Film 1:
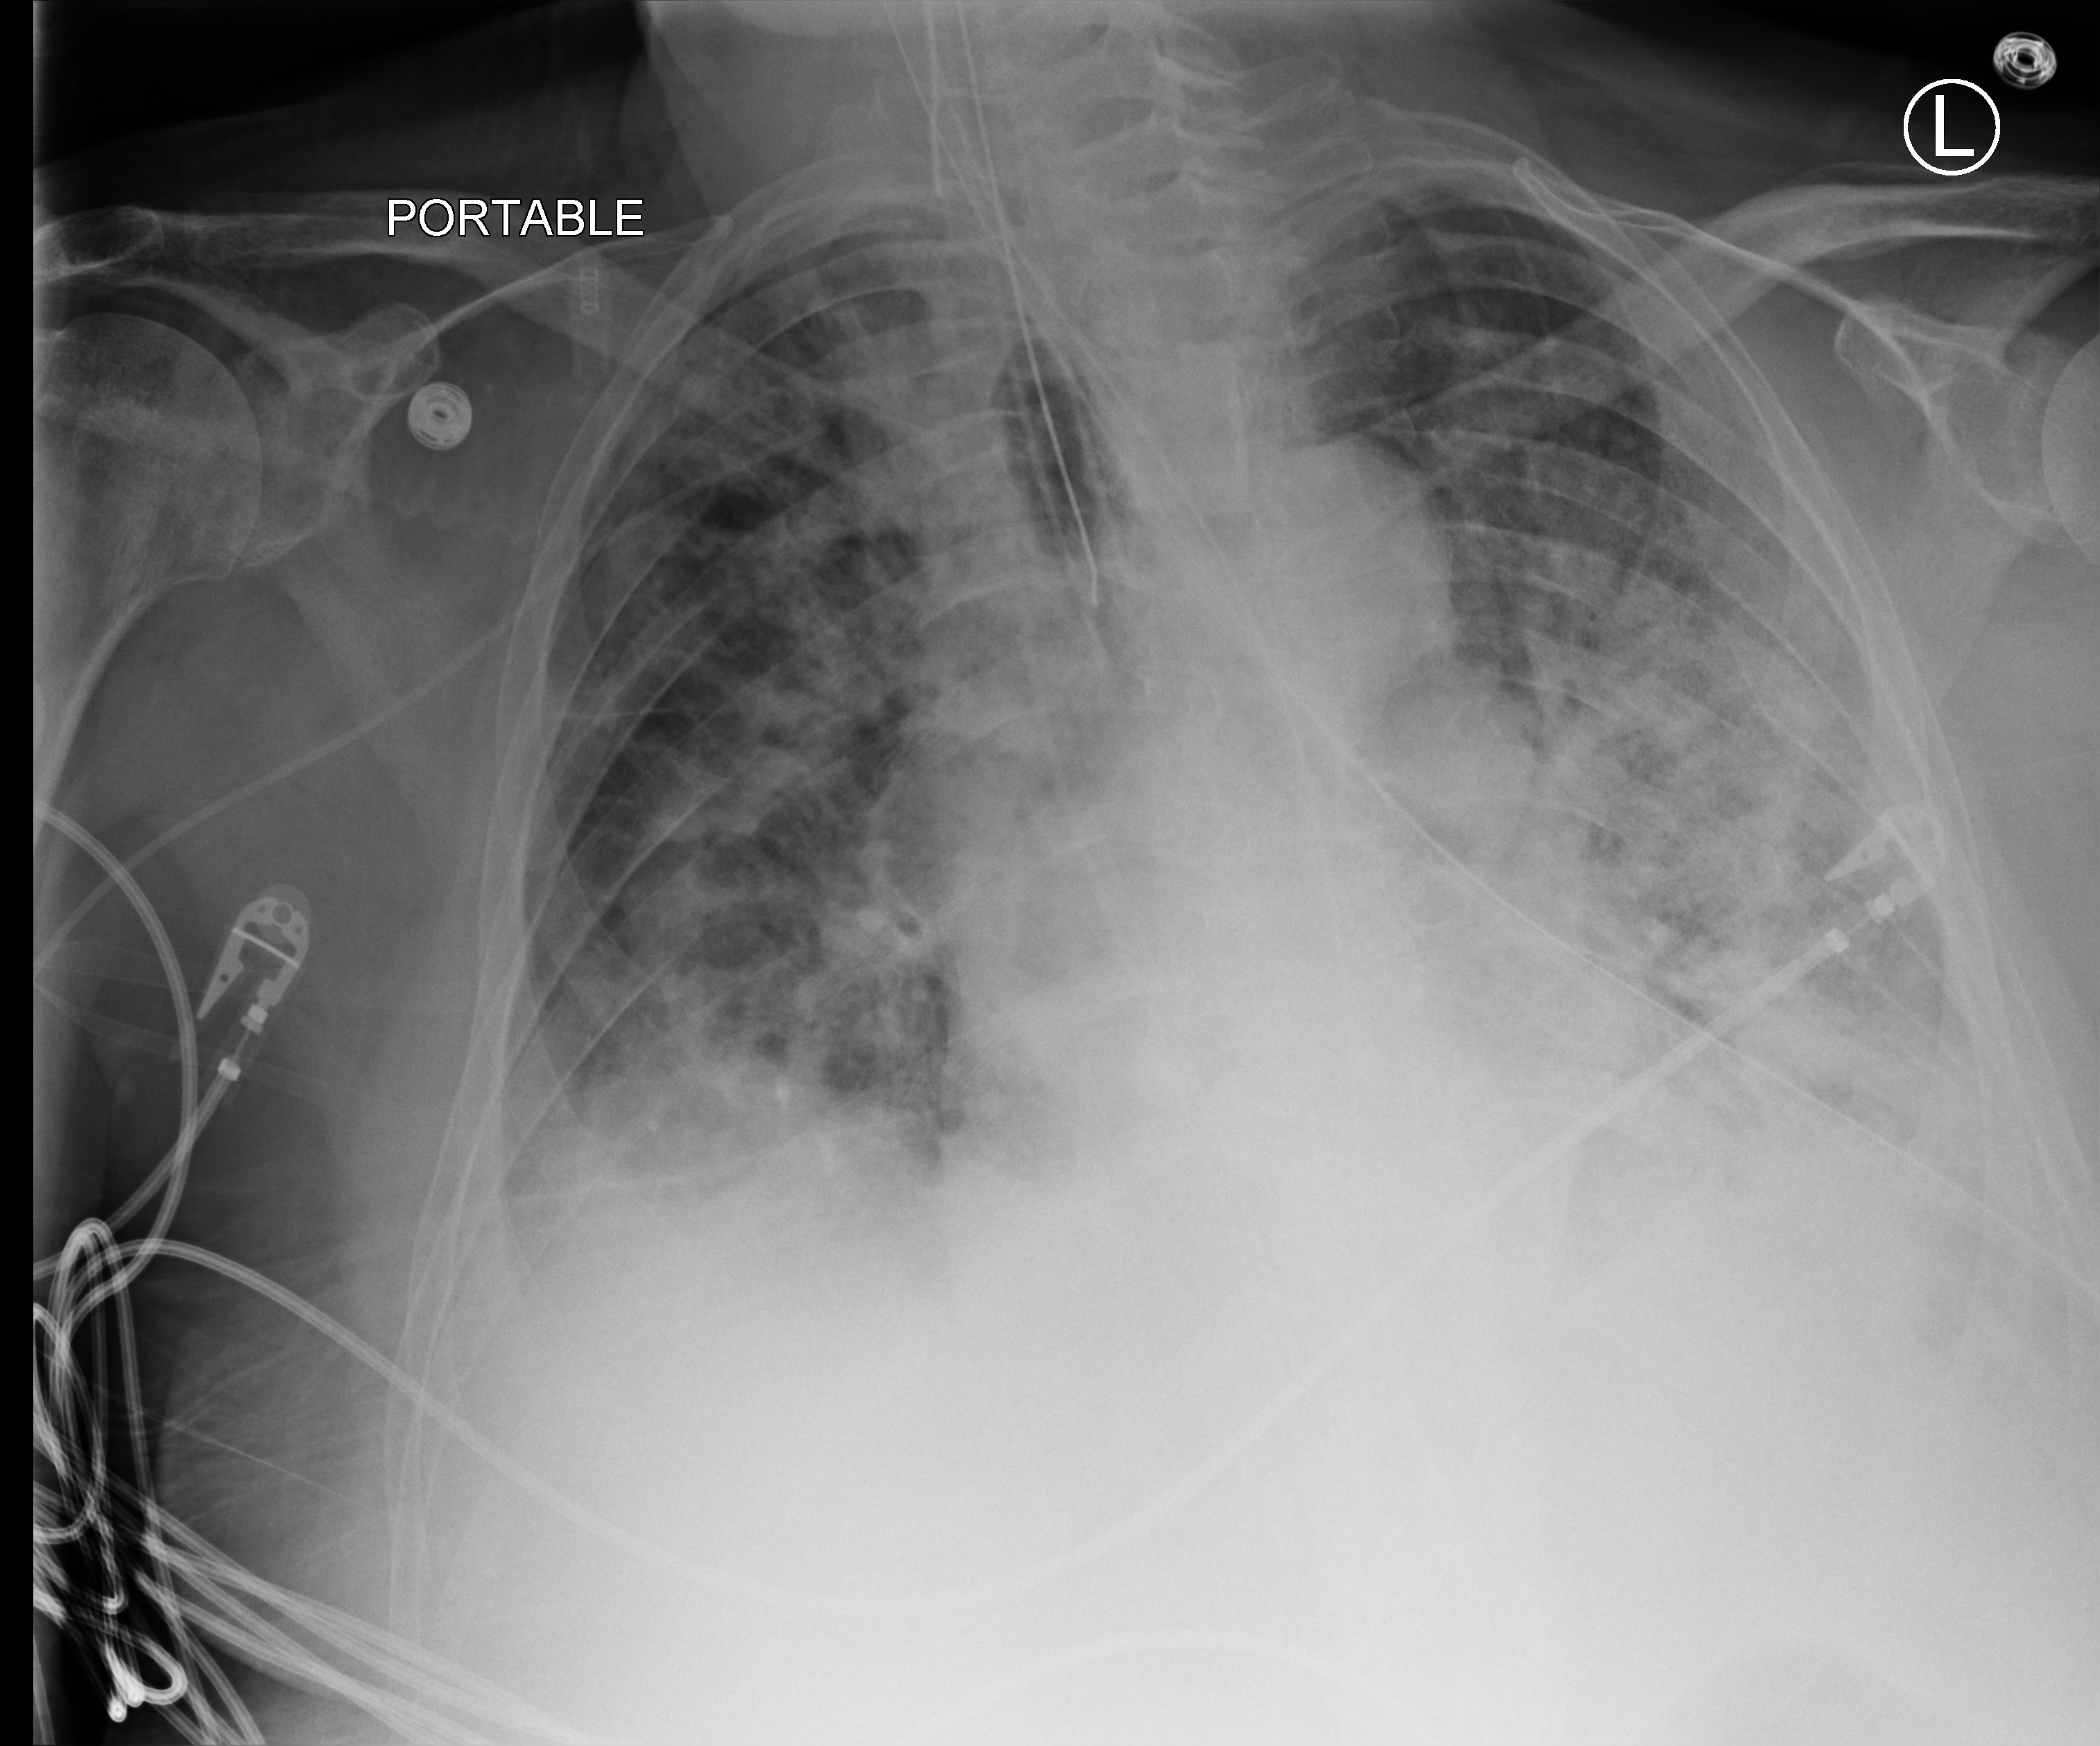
Frontal chest radiograph.
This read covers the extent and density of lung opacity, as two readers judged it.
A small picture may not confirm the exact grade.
Right lung: mixed opacity, mostly consolidation, involving over 75%. Left lung: mixed opacity, mostly consolidation, involving over 75%.
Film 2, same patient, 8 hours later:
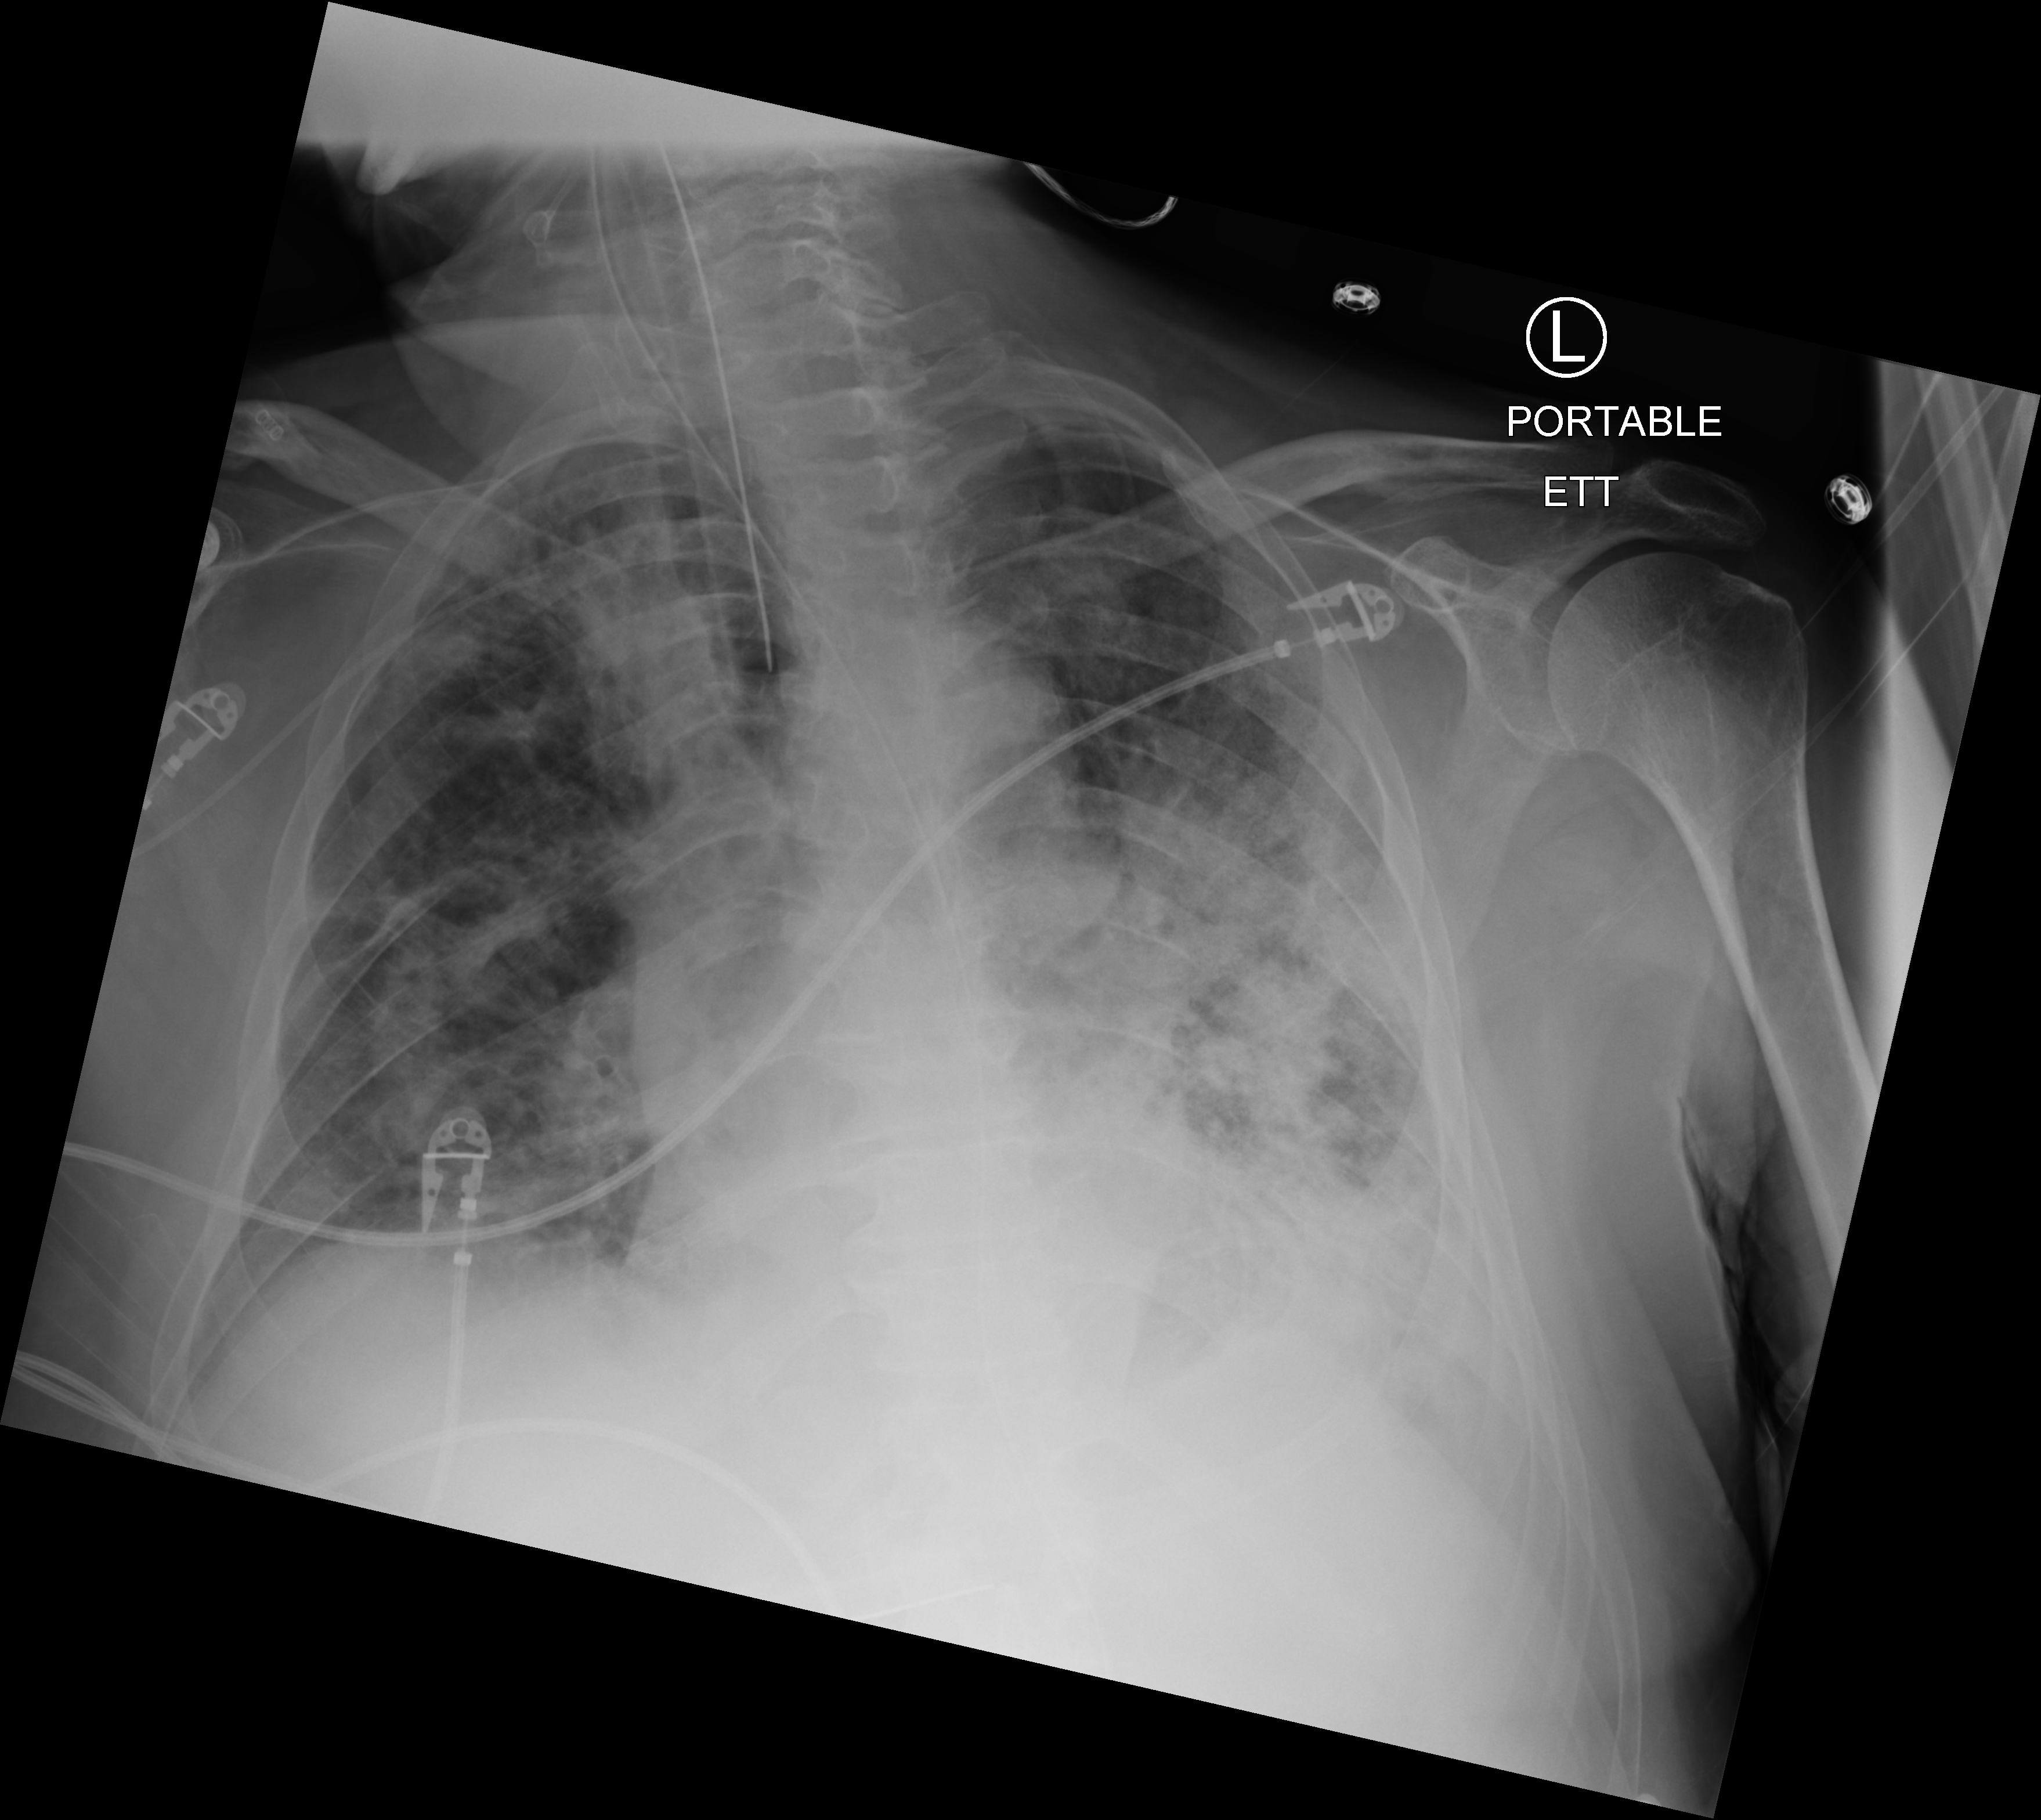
Right lung: mixed opacity, mostly consolidation, involving over 75%. Left lung: mixed opacity, mostly consolidation, involving over 75%.
Mean total extent is 8 of 8 on both the first and the last film.